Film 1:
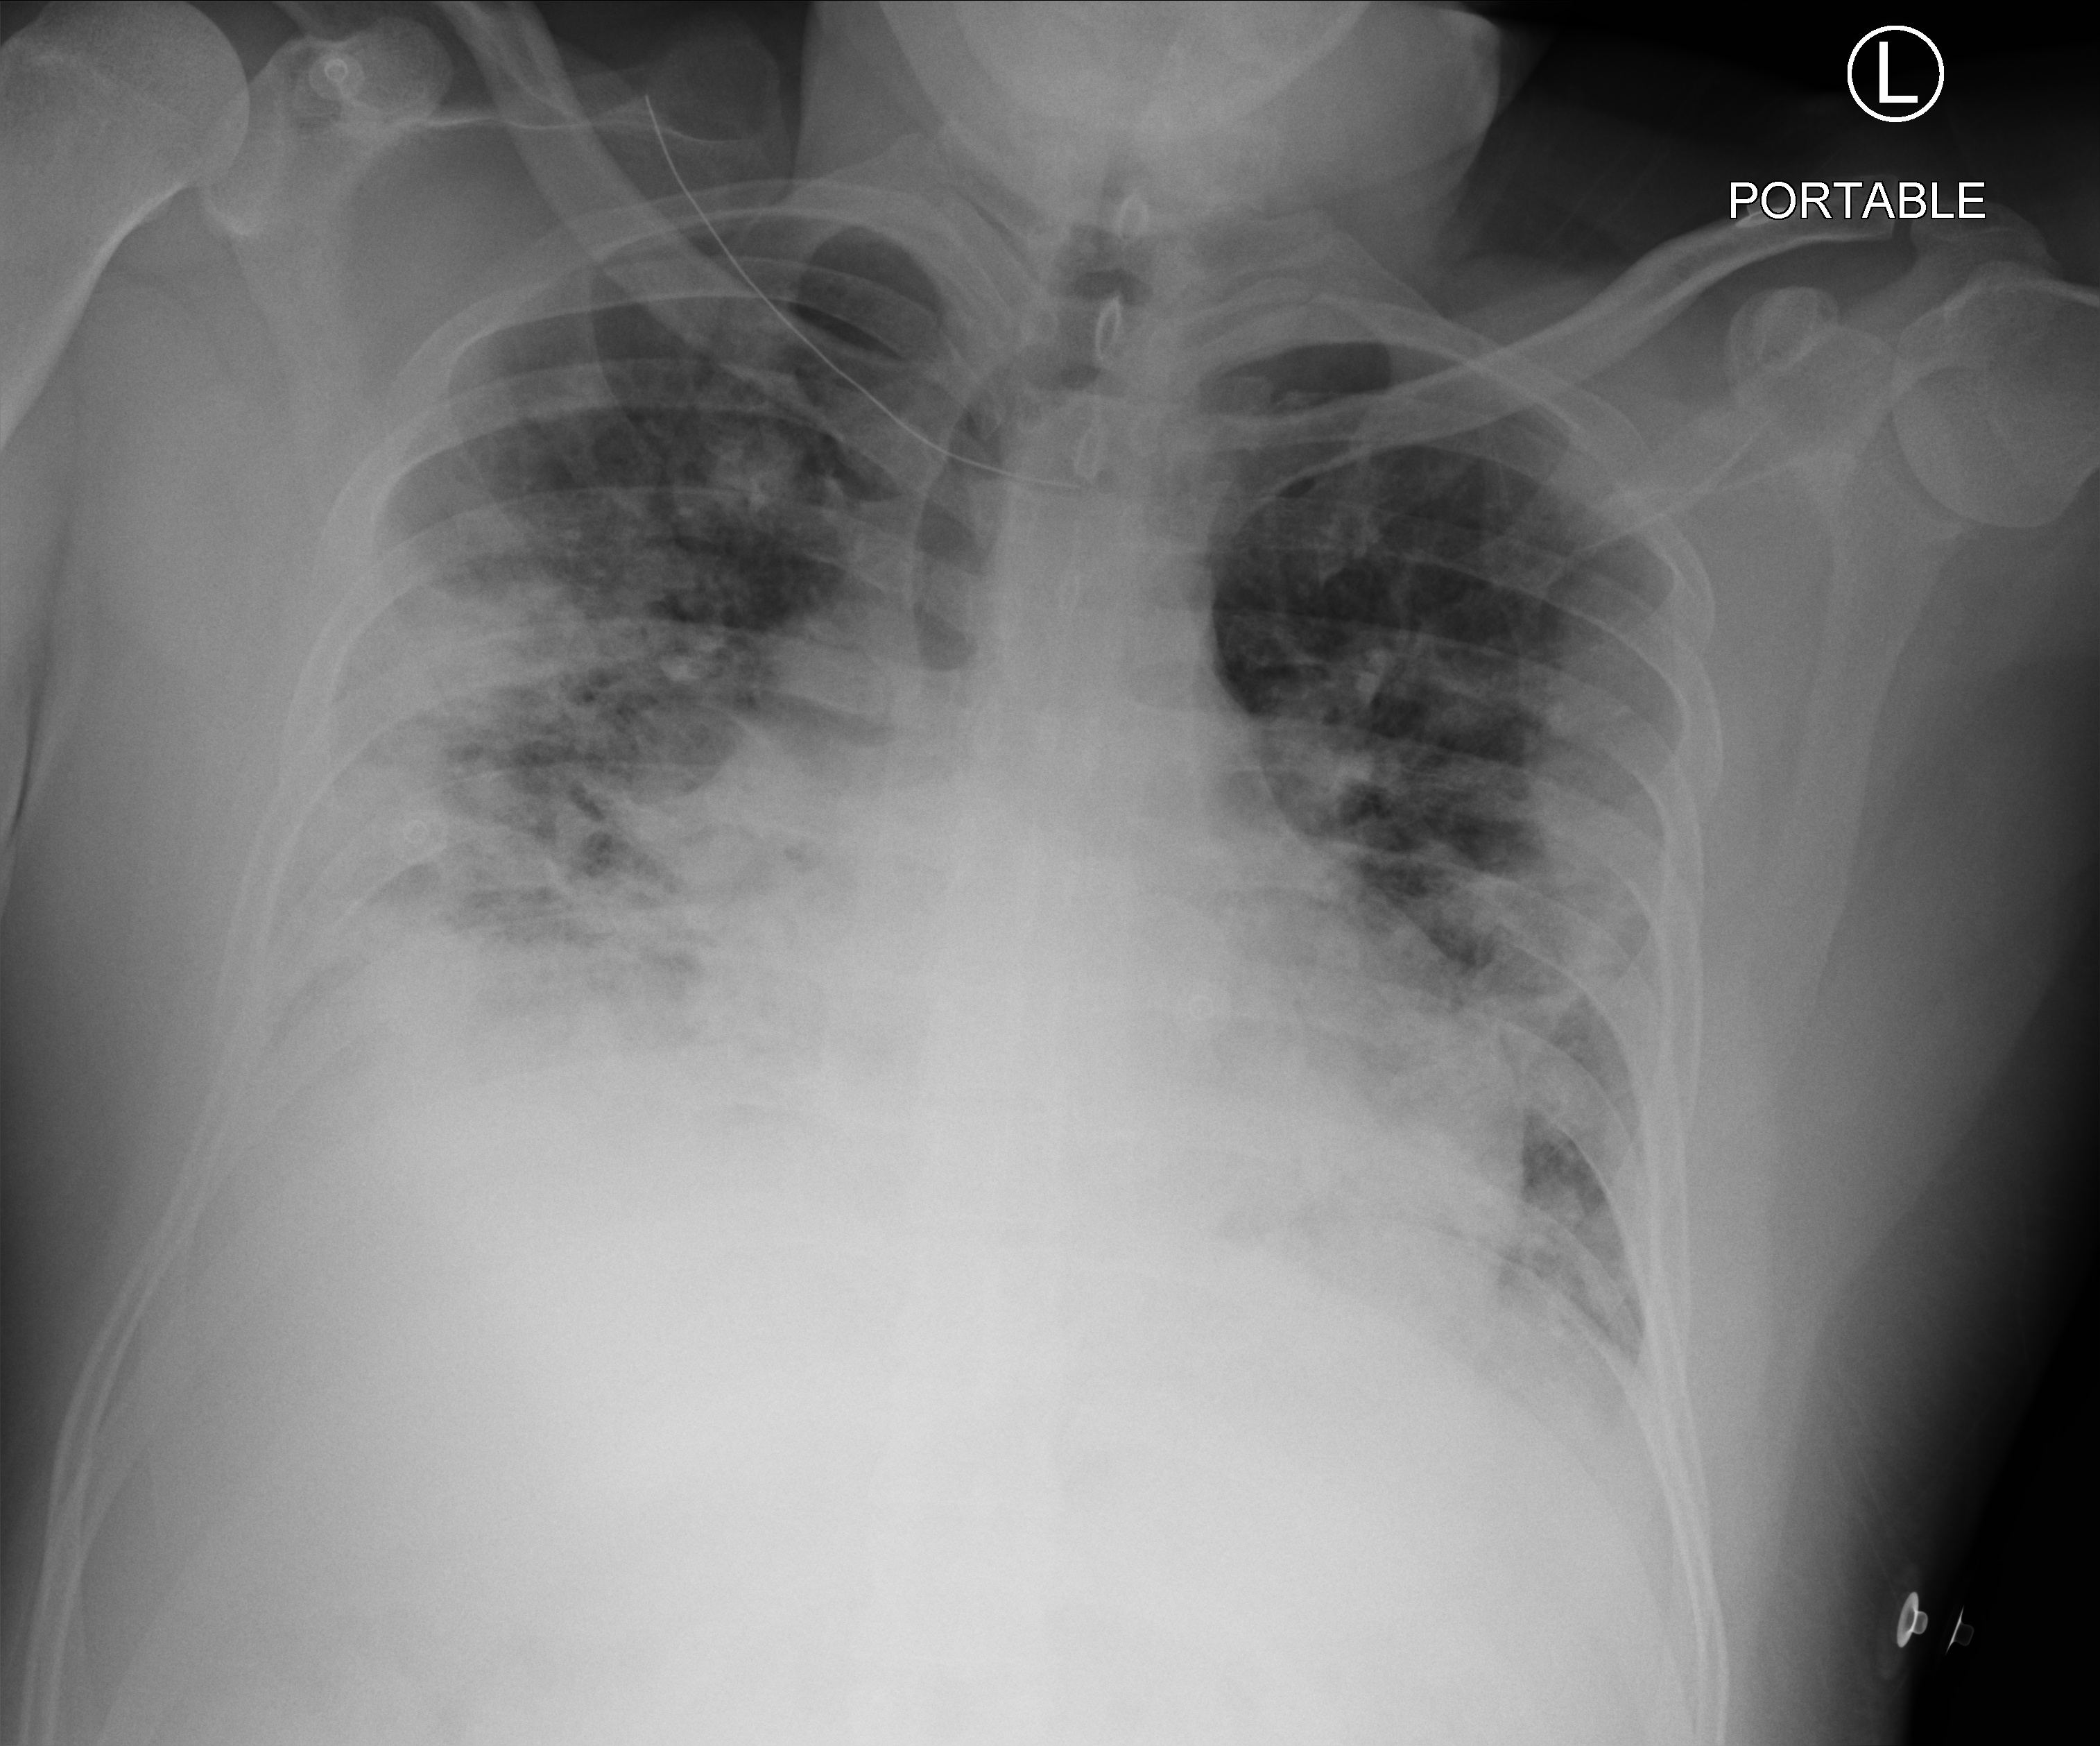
Frontal chest film.
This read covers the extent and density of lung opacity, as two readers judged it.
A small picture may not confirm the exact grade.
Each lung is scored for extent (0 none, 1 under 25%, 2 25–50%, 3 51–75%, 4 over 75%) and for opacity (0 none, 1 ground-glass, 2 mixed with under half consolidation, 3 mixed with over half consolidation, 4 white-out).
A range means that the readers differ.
Right lung extent 3, opacity 3; left lung extent 3, opacity 2. Mean totals: extent 6 of 8, opacity 5 of 8.
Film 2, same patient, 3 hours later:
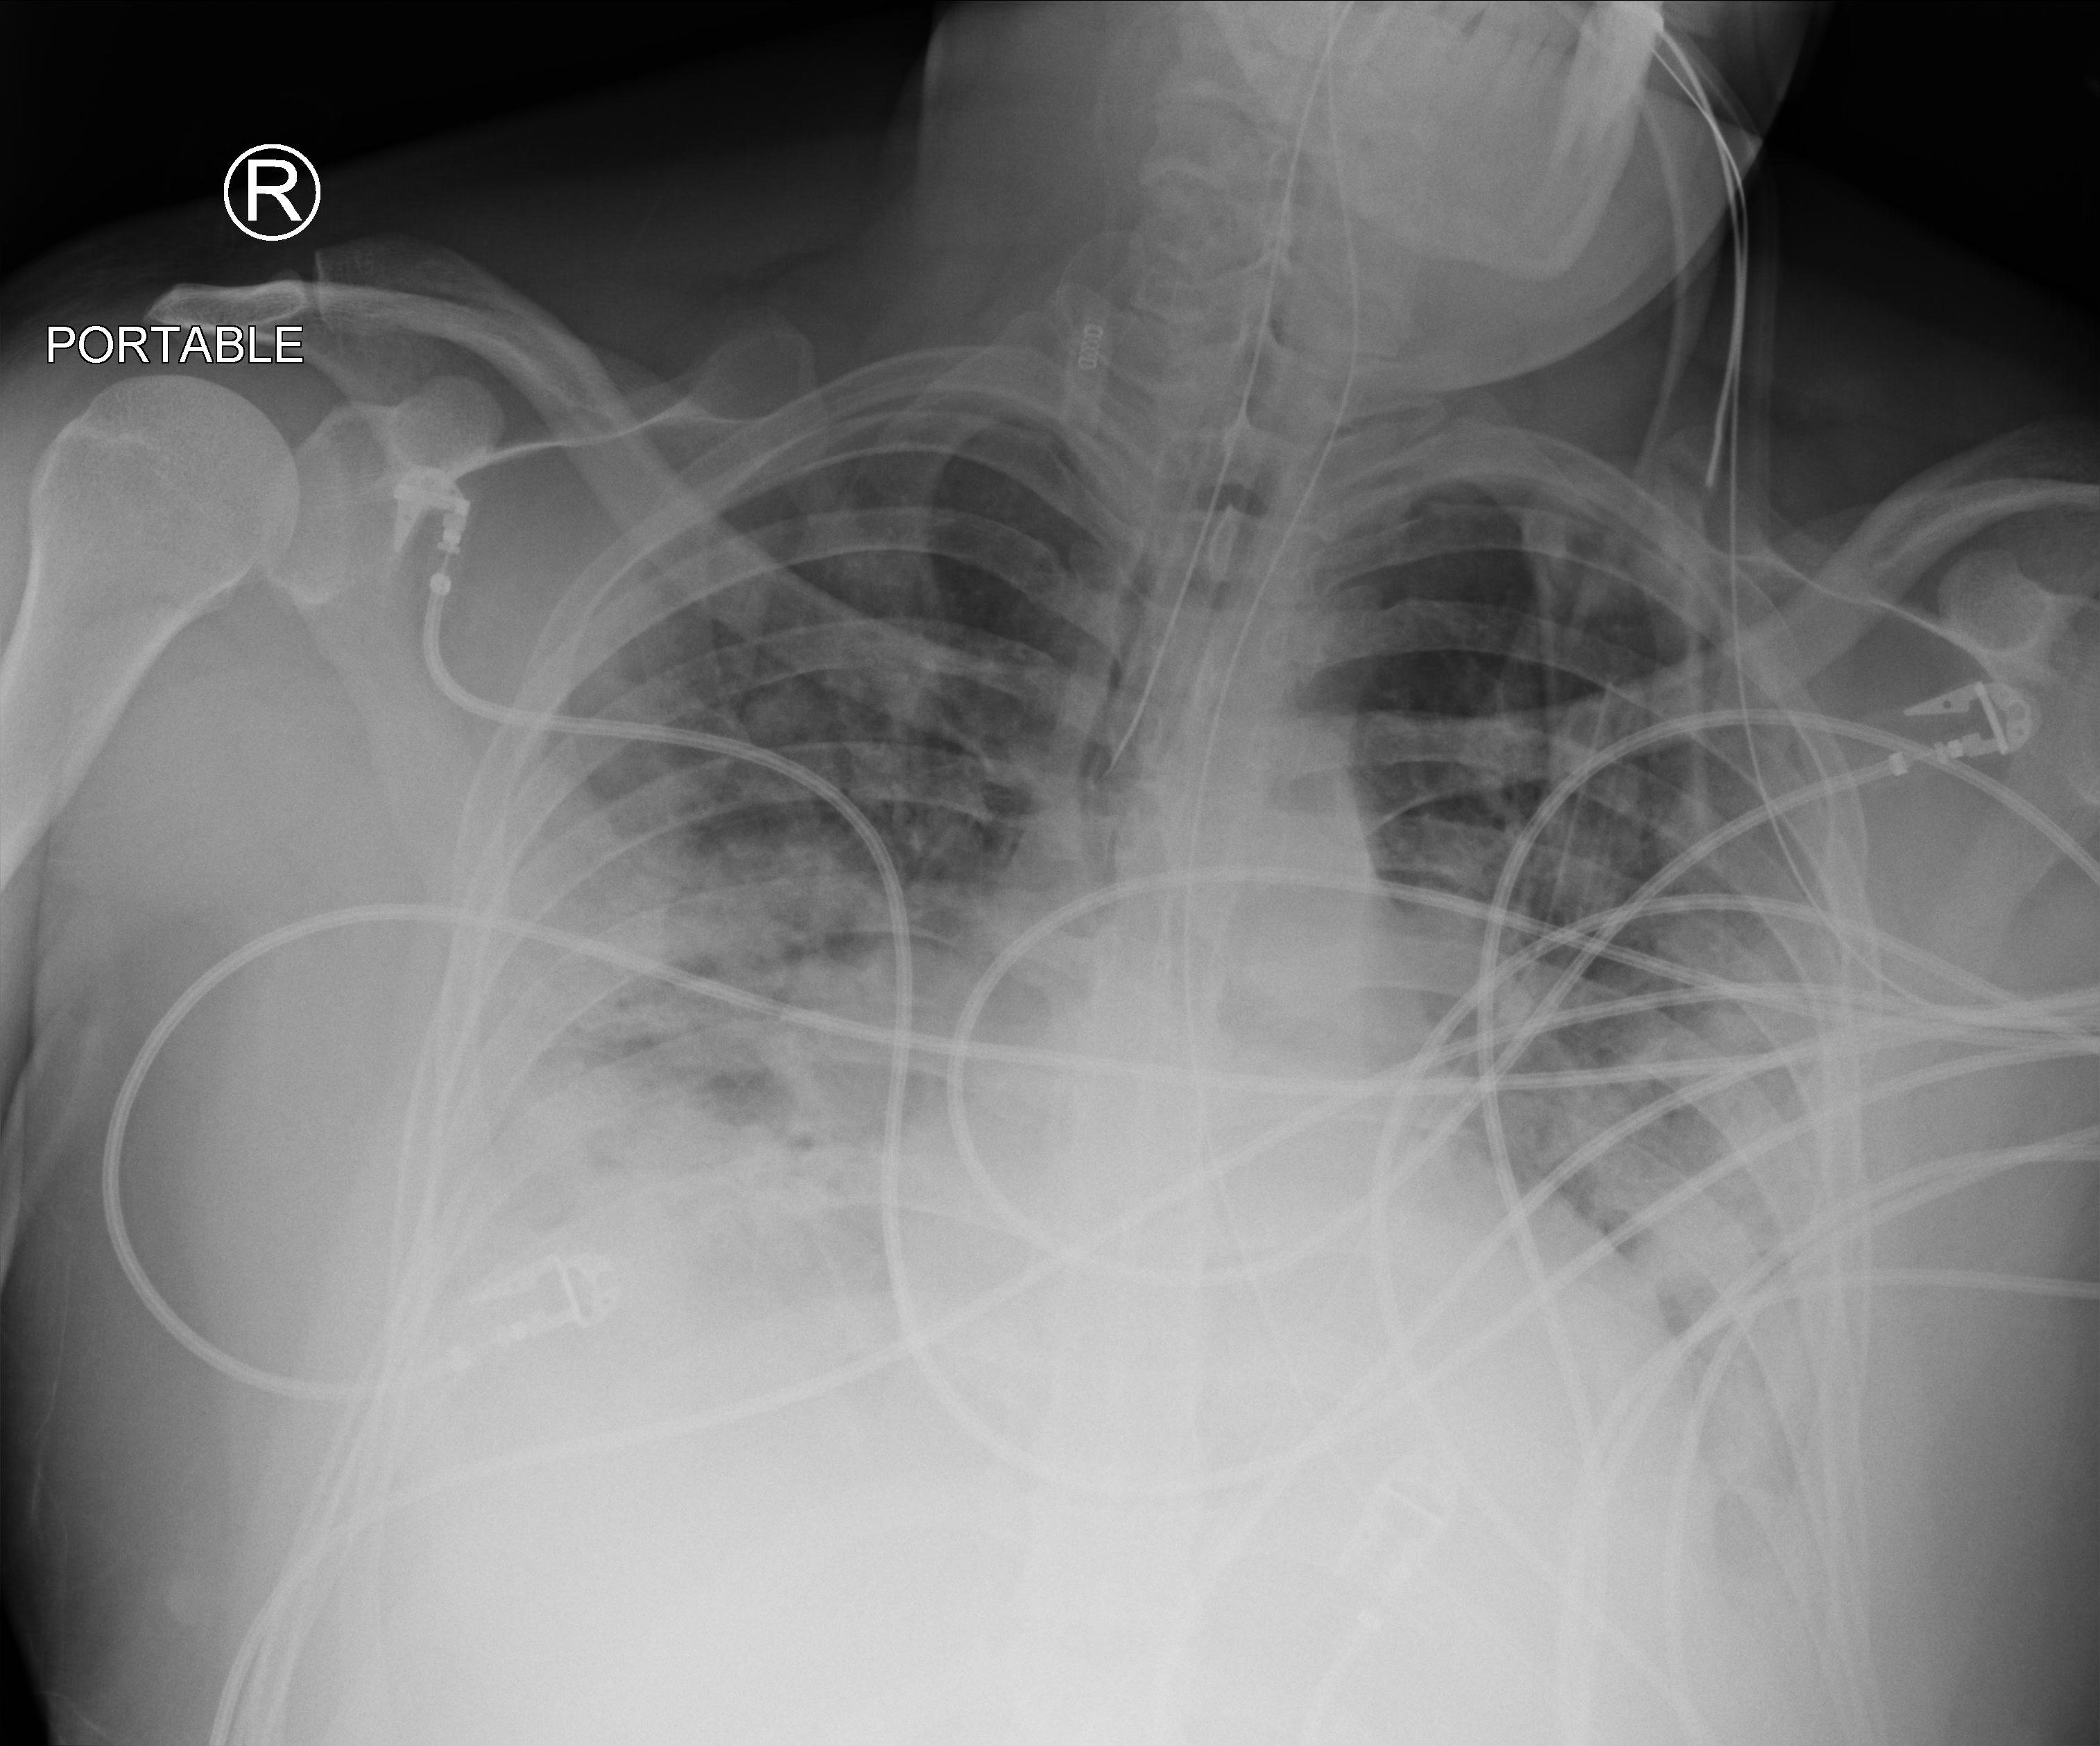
Right lung extent 3, opacity 3; left lung extent 2–3, opacity 2. Mean totals: extent 5.5 of 8, opacity 5 of 8.
From the first film to the last, mean total extent fell from 6 to 5.5 of 8.